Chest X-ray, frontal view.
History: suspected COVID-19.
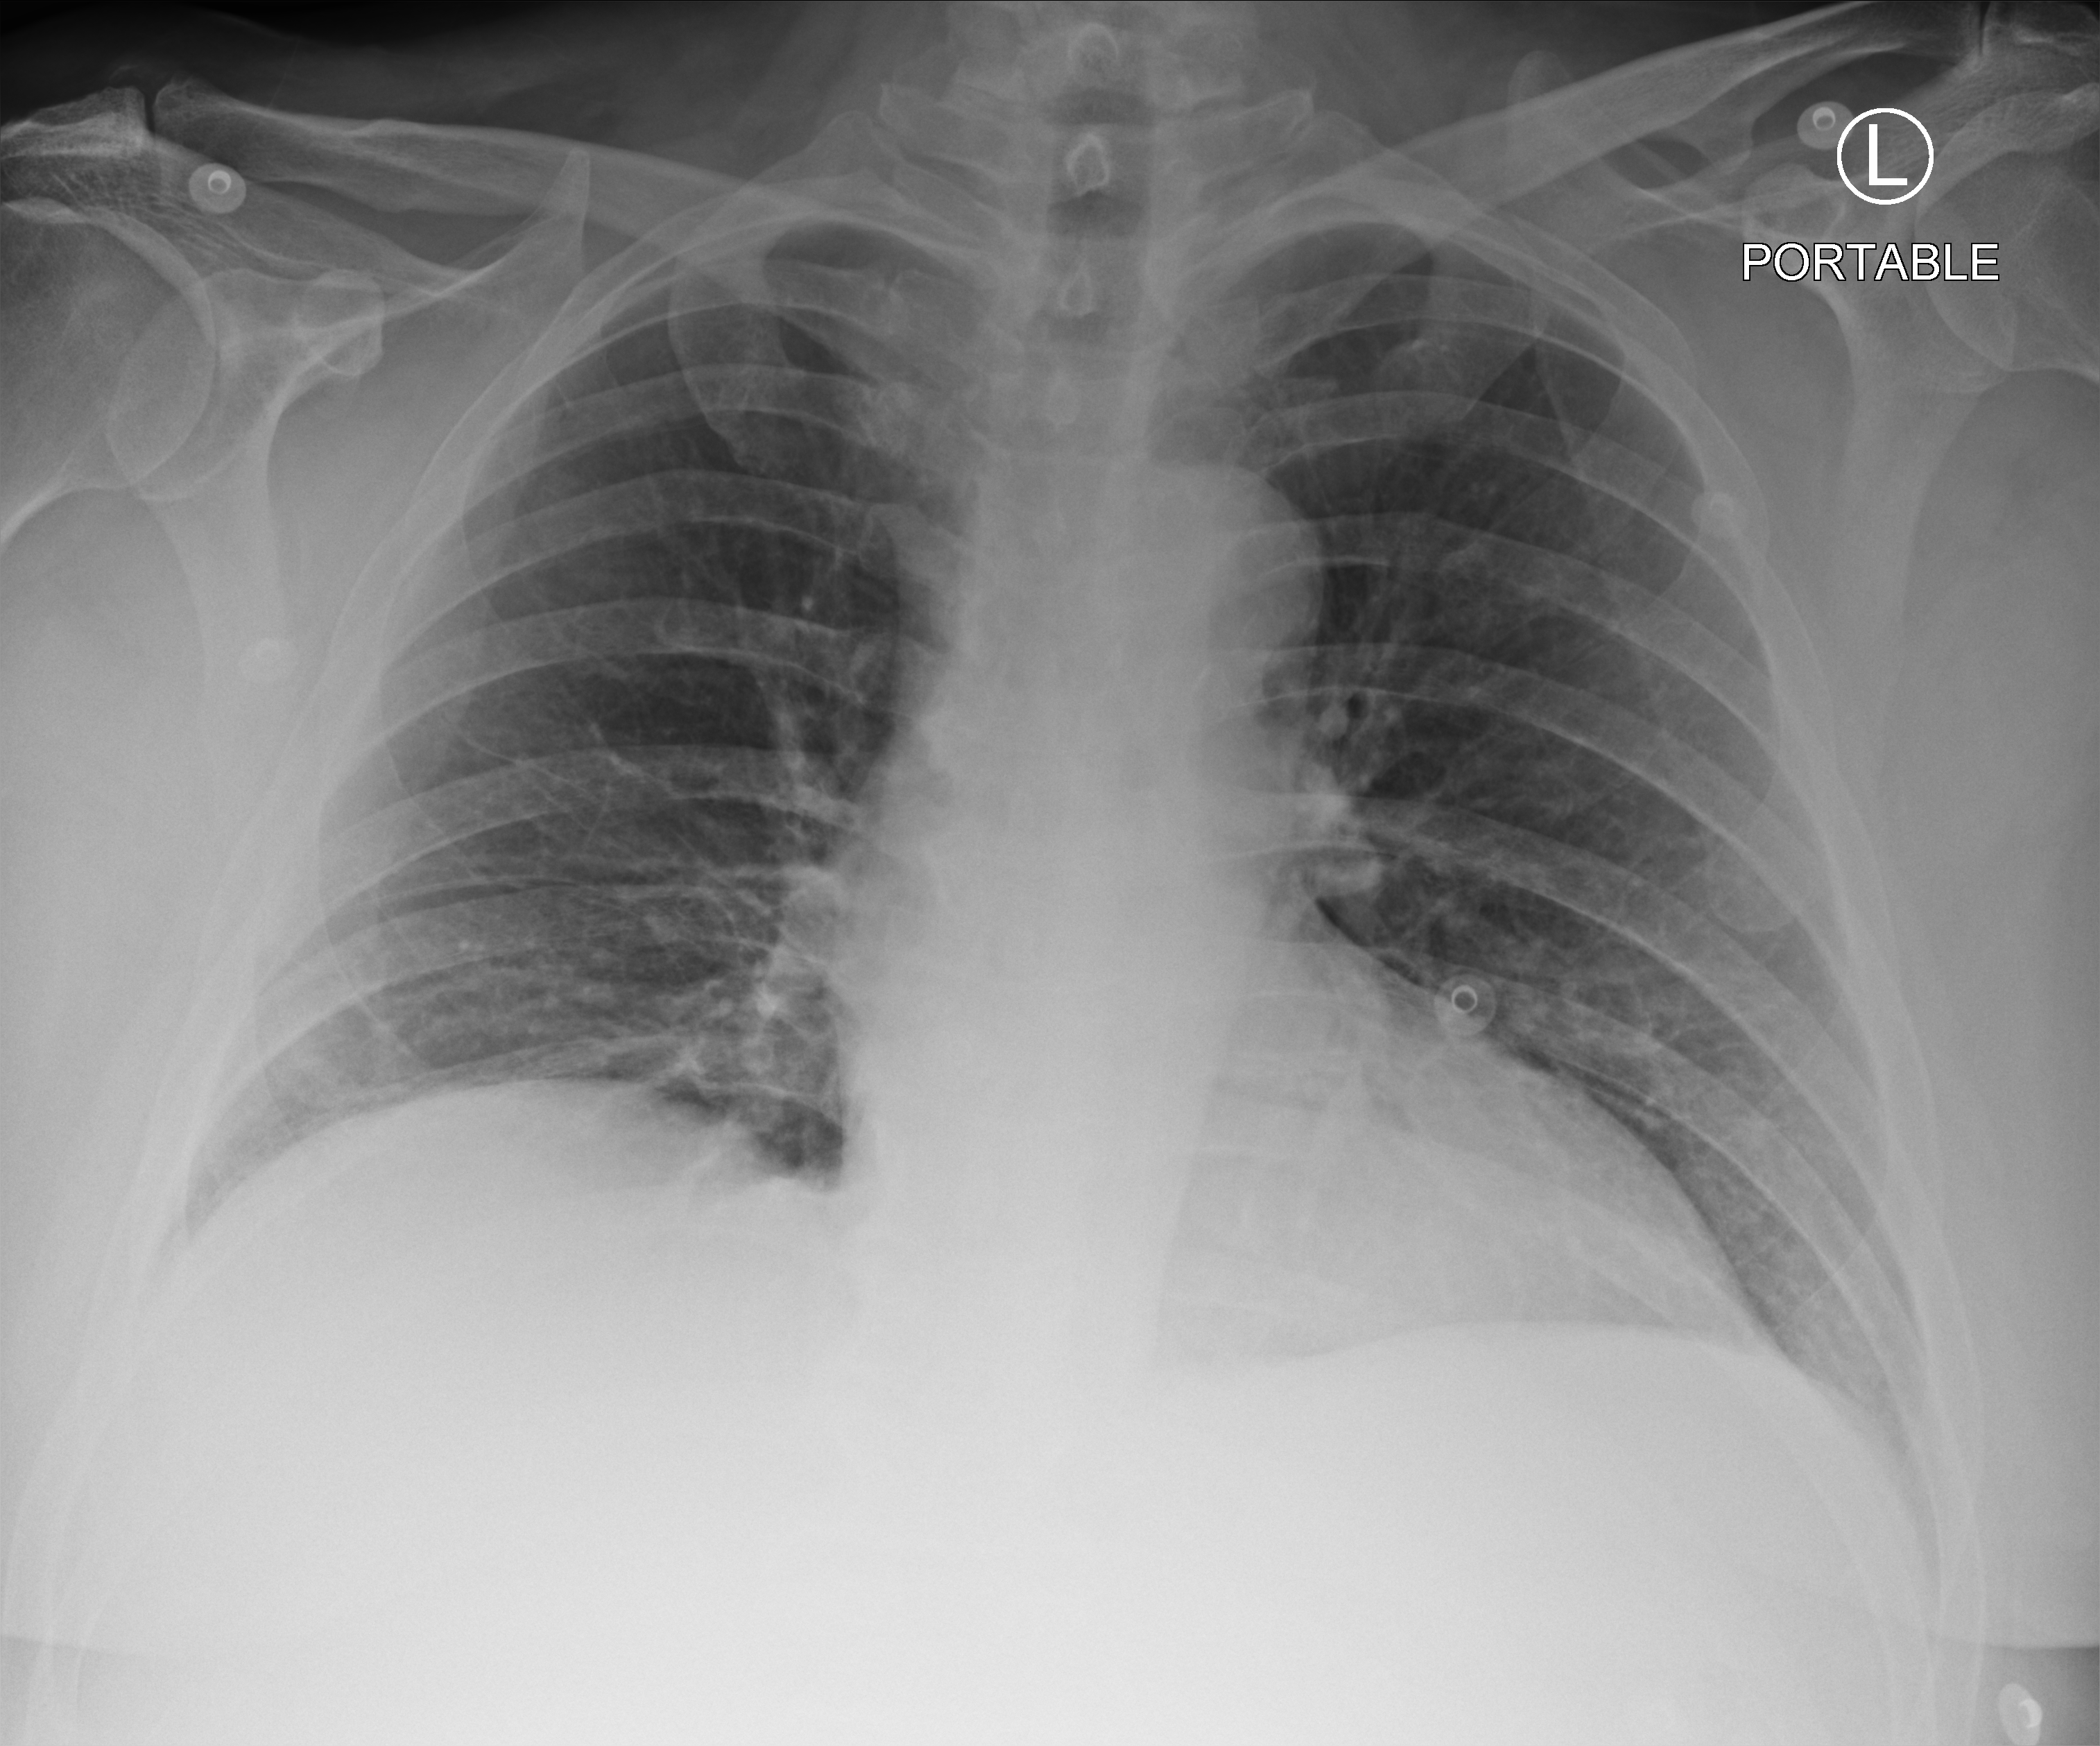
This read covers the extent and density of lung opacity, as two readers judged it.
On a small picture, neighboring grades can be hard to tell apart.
Both lungs are clear of ground-glass opacity and consolidation.